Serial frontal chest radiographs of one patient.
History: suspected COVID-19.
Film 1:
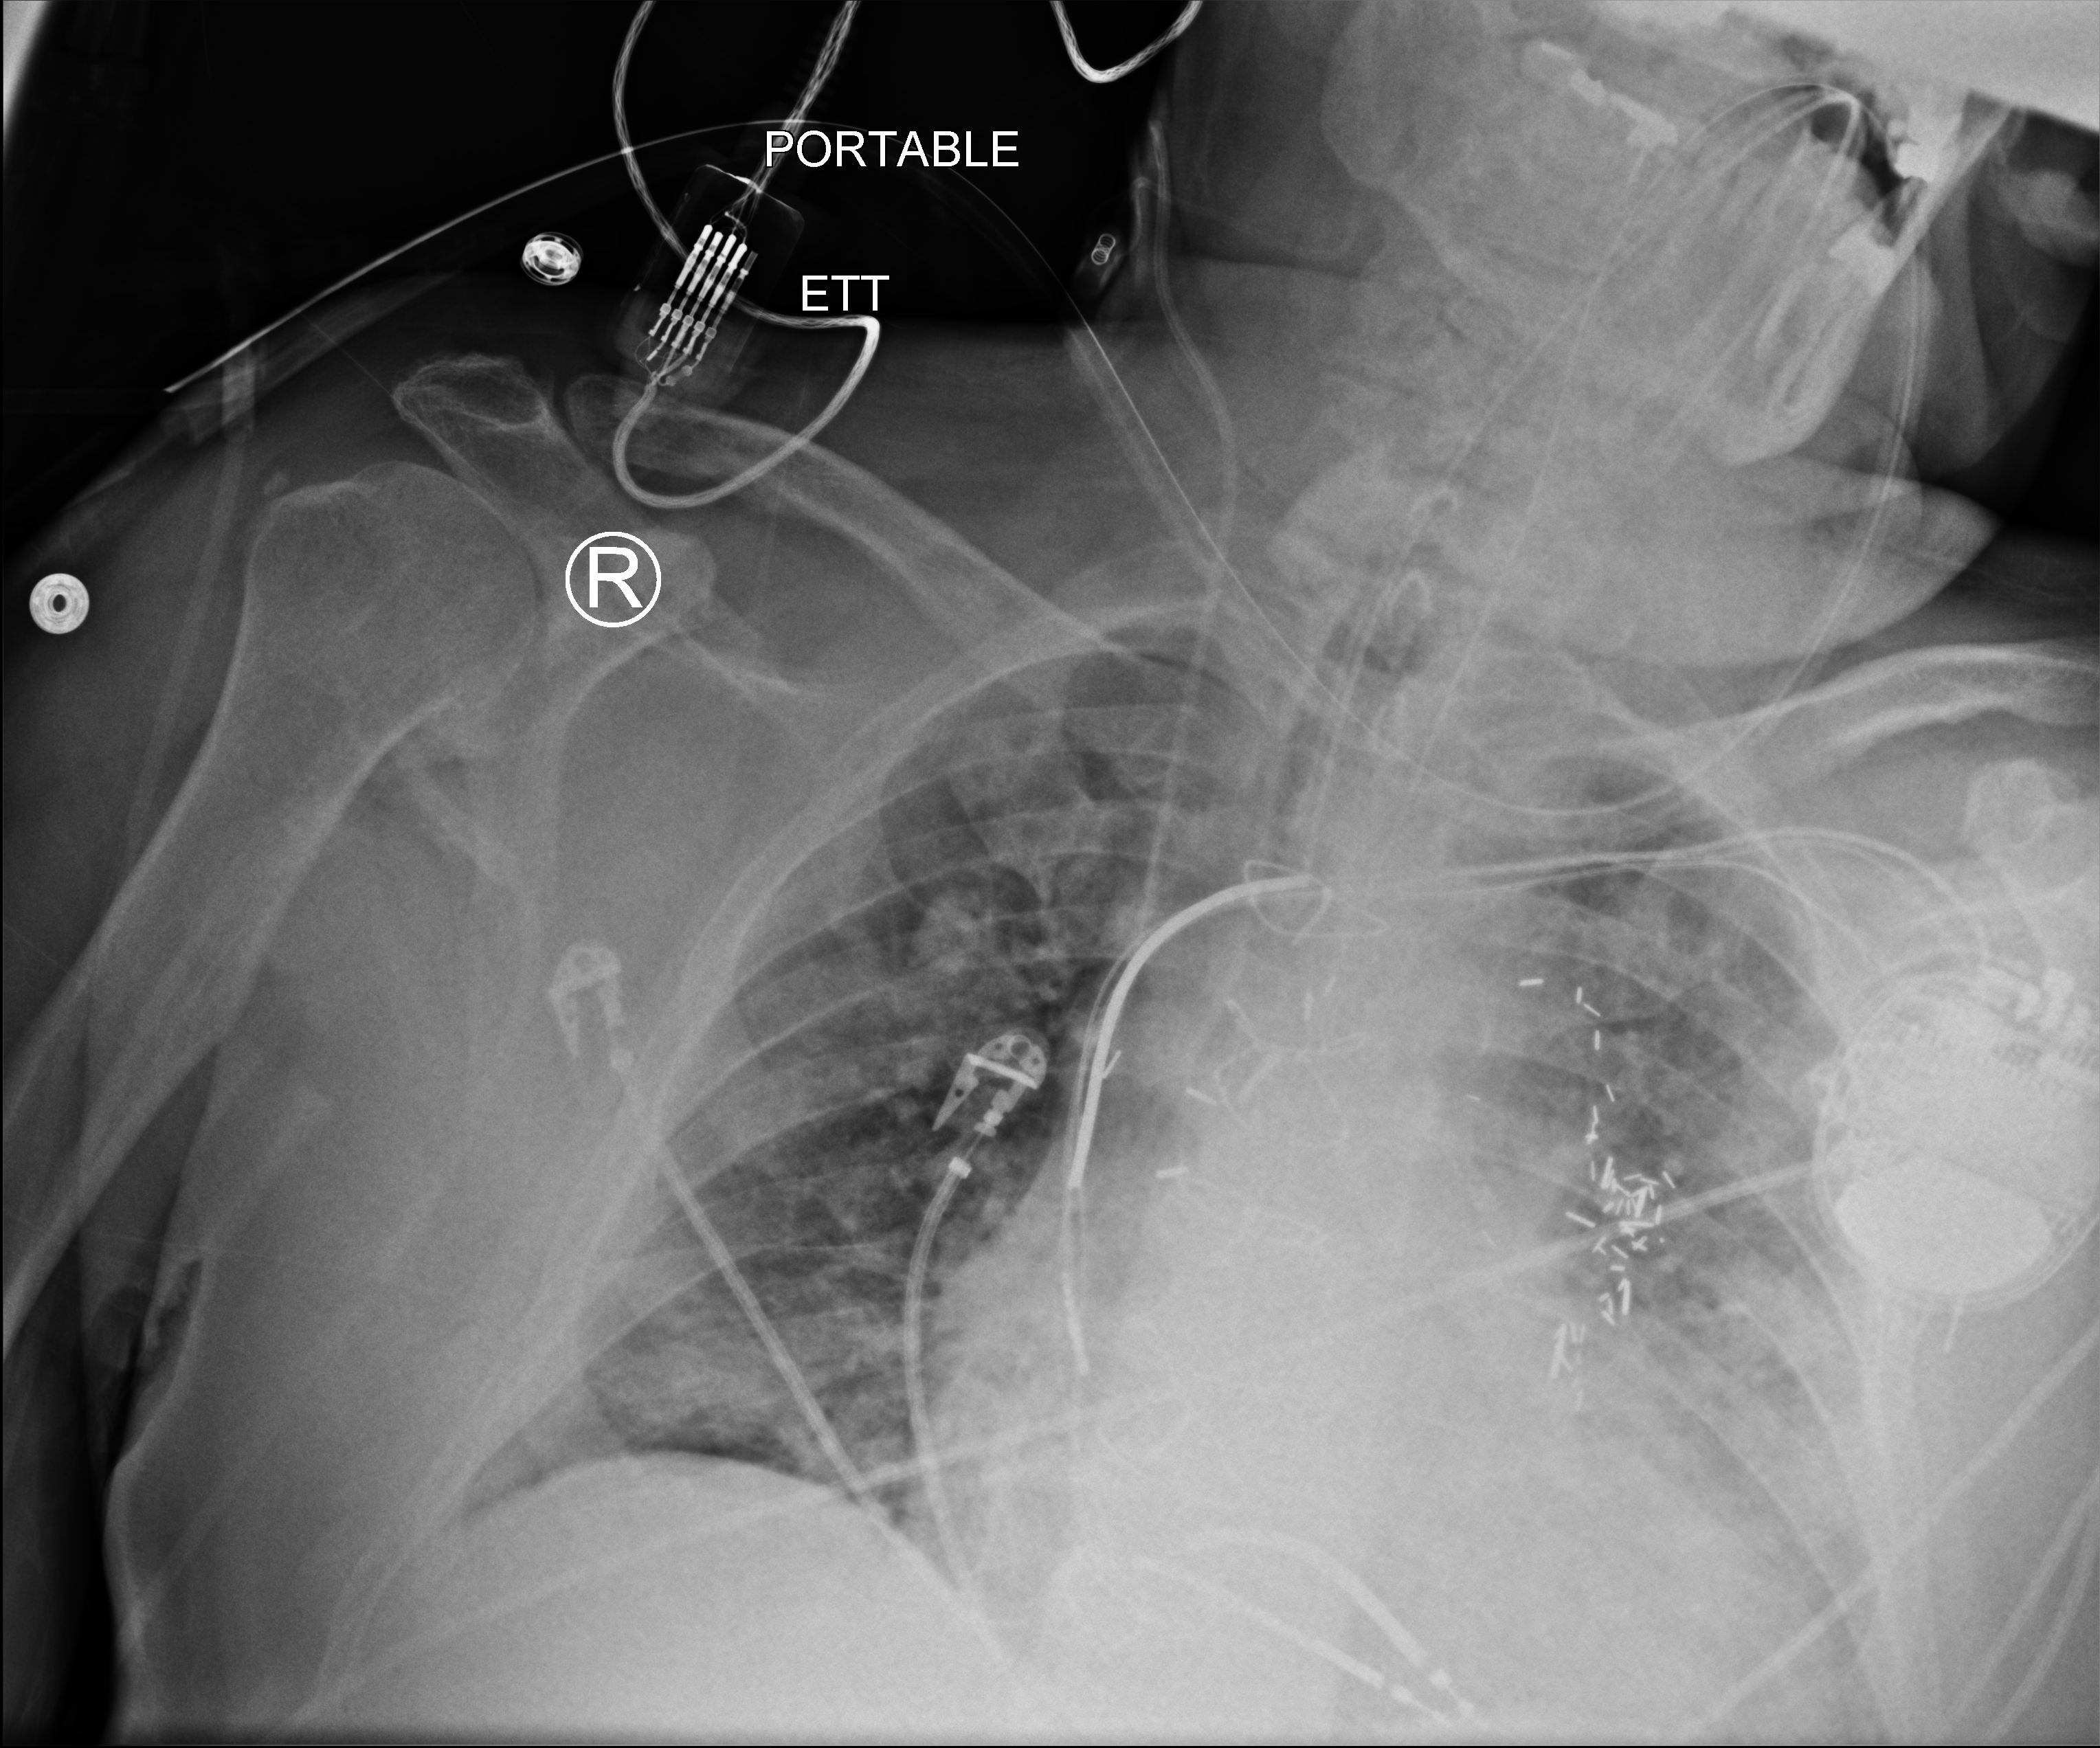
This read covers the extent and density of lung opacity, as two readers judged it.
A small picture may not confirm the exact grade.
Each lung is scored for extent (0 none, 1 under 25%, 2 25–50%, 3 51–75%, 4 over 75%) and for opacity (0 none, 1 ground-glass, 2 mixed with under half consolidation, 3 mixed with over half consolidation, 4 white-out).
Reader 1: extent right 4, left 3 (total 7); opacity right 1, left 1 (total 2).
Reader 2: extent right 4, left 4 (total 8); opacity right 2, left 2 (total 4).
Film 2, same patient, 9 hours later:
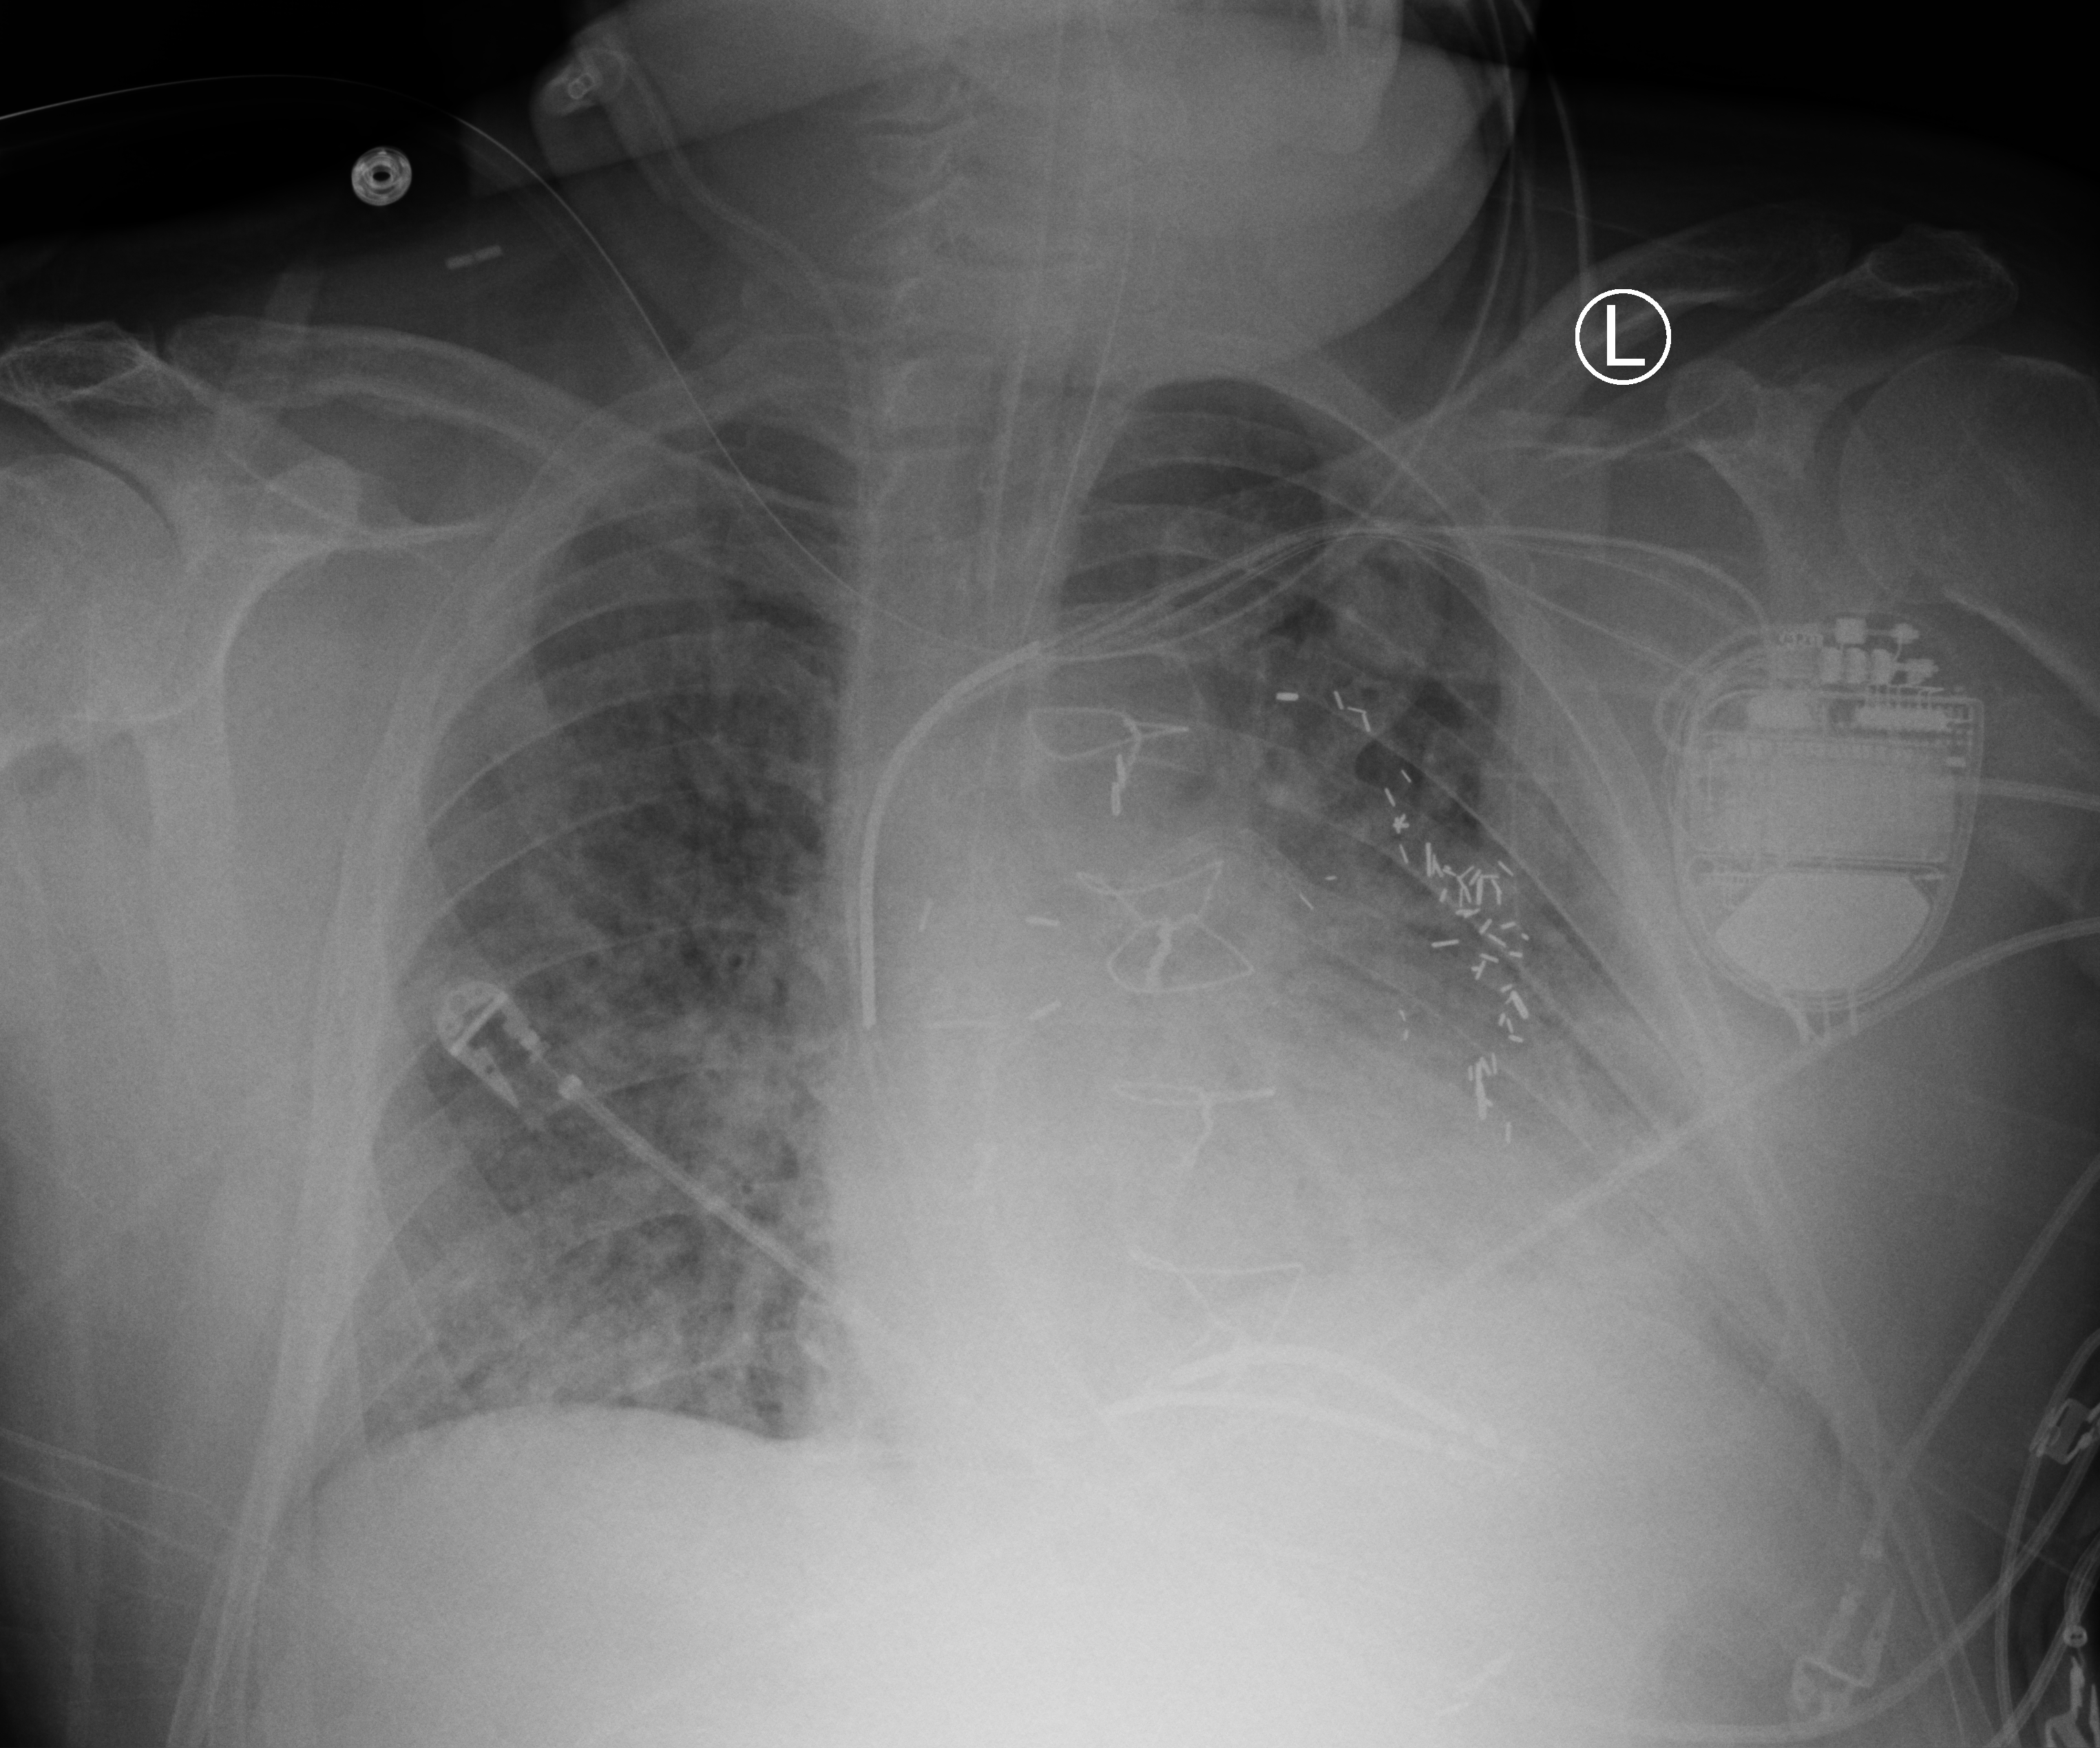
Reader 1: extent right 3, left 3 (total 6); opacity right 1, left 1 (total 2).
Reader 2: extent right 3, left 3 (total 6); opacity right 2, left 2 (total 4).
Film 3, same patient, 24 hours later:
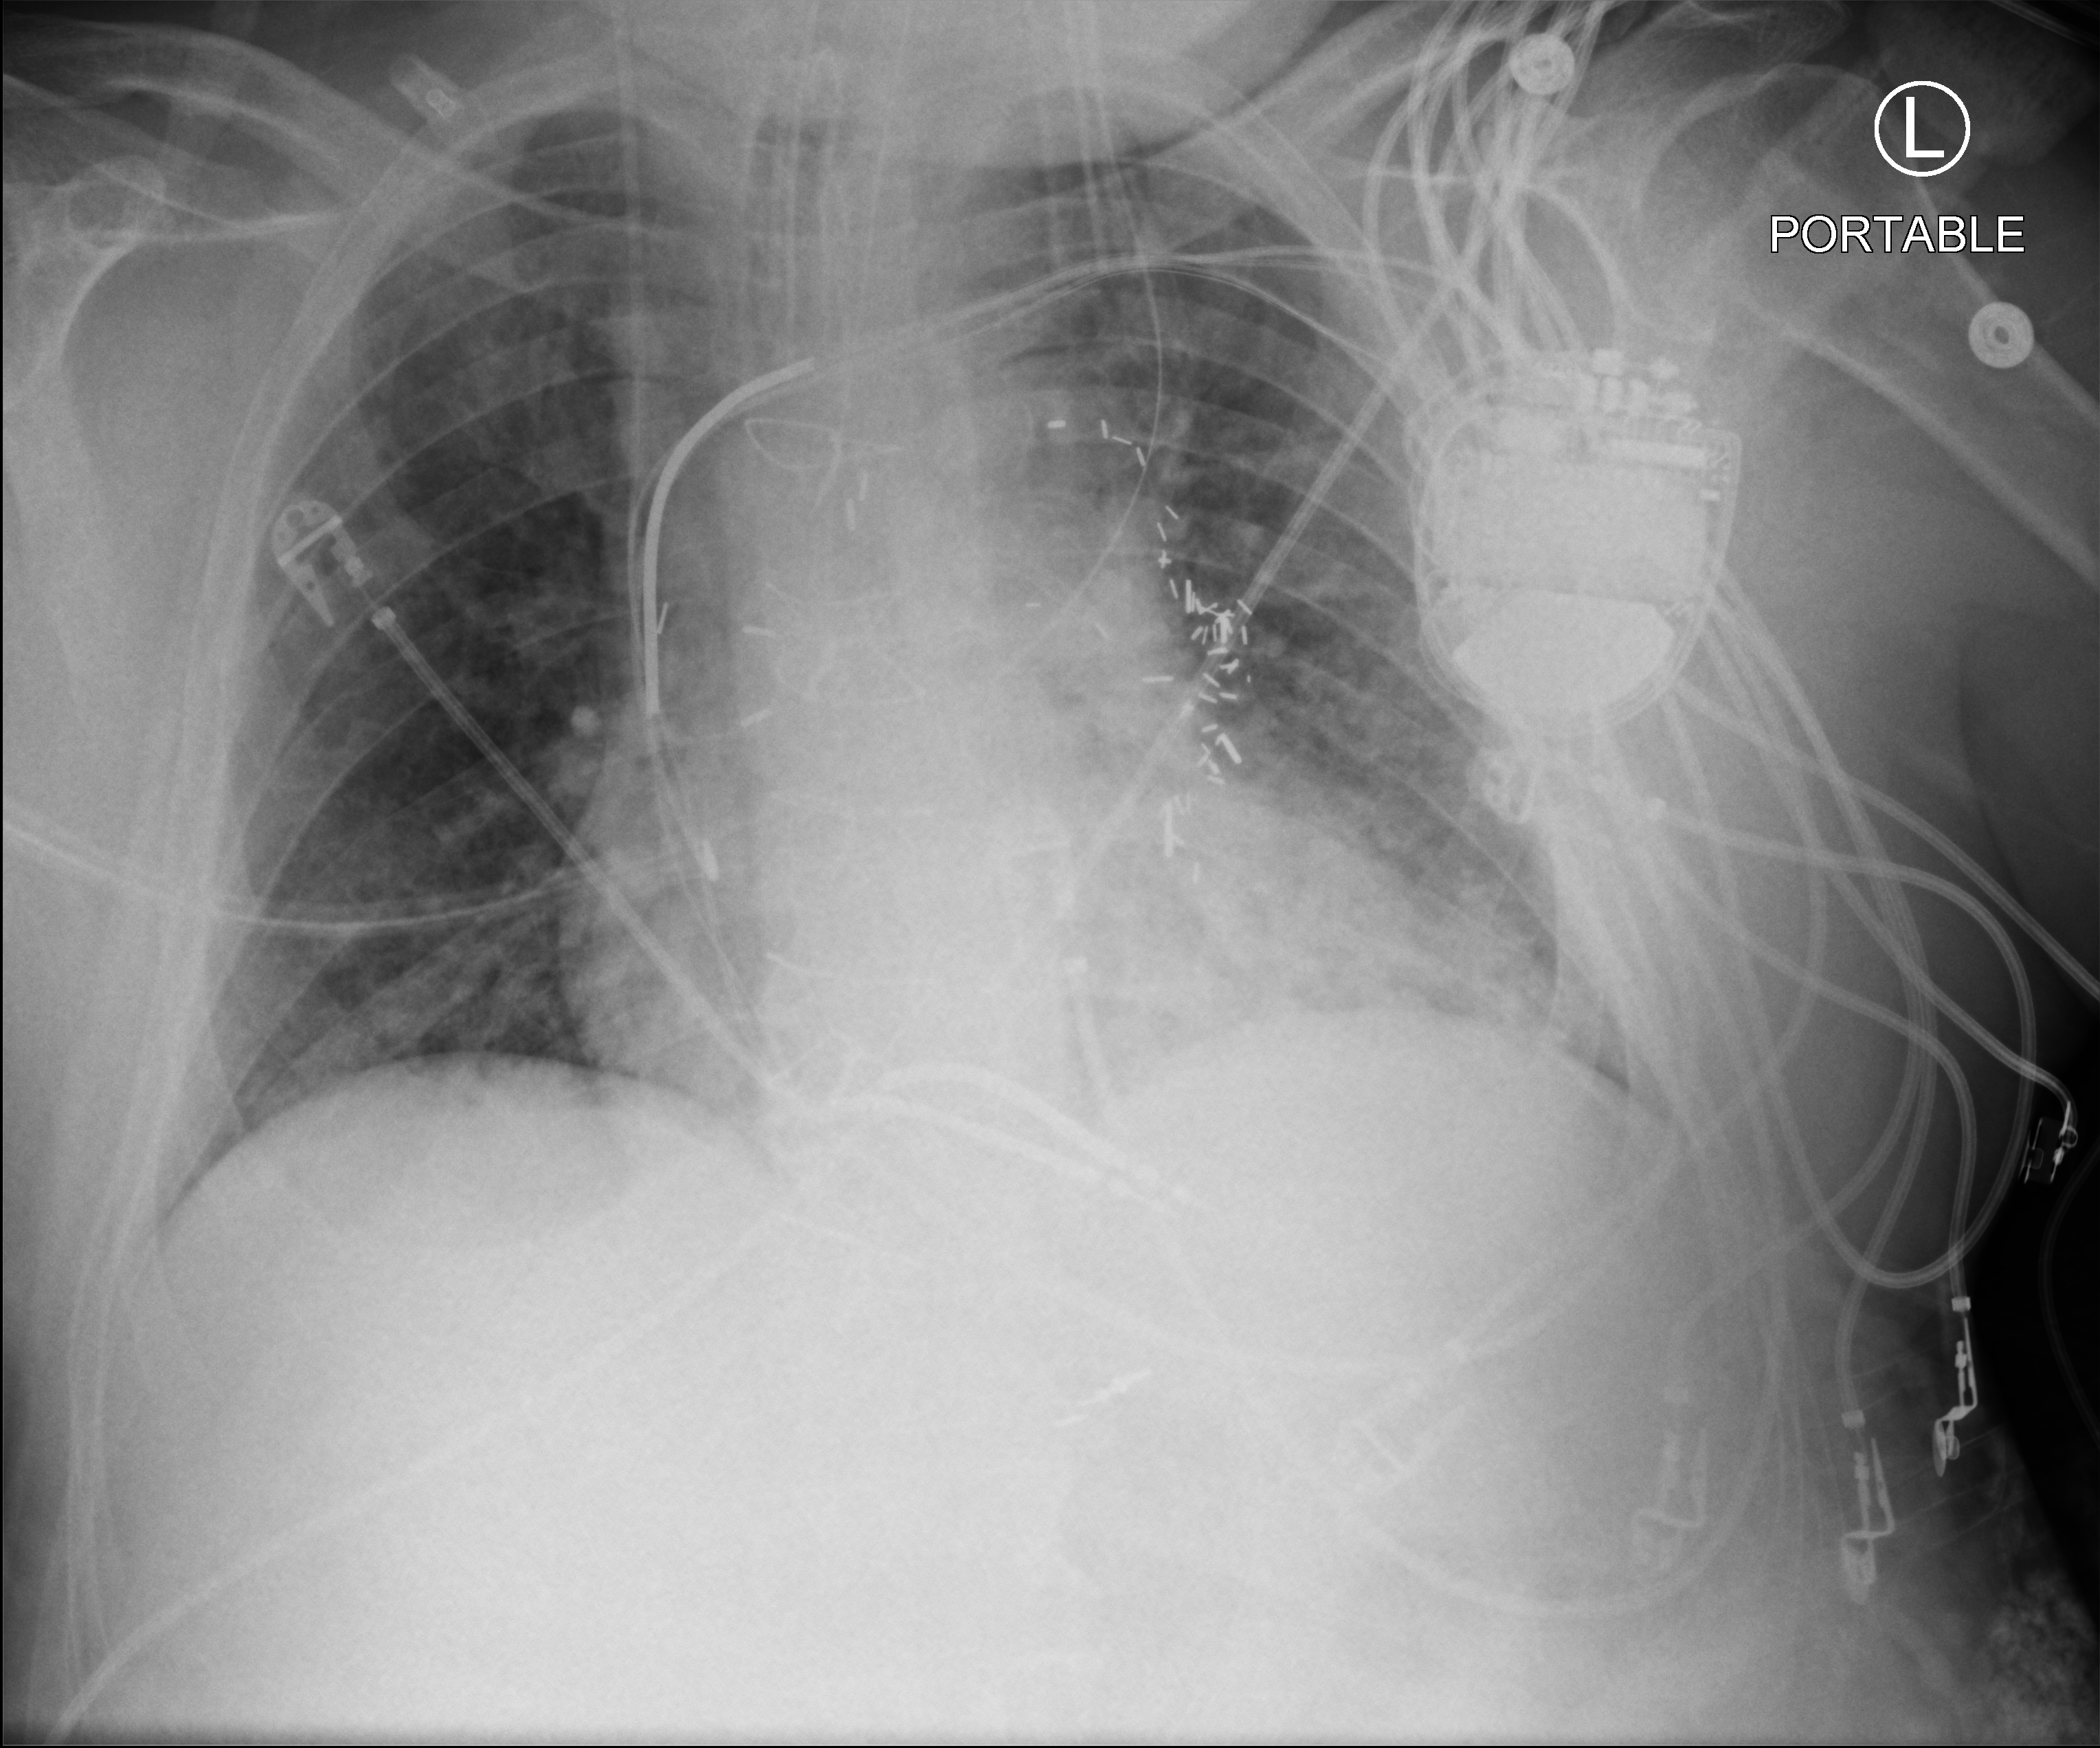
Reader 1: extent right 2, left 2 (total 4); opacity right 1, left 1 (total 2).
Reader 2: extent right 1, left 3 (total 4); opacity right 1, left 2 (total 3).
From the first film to the last, mean total extent fell from 7.5 to 4 of 8.